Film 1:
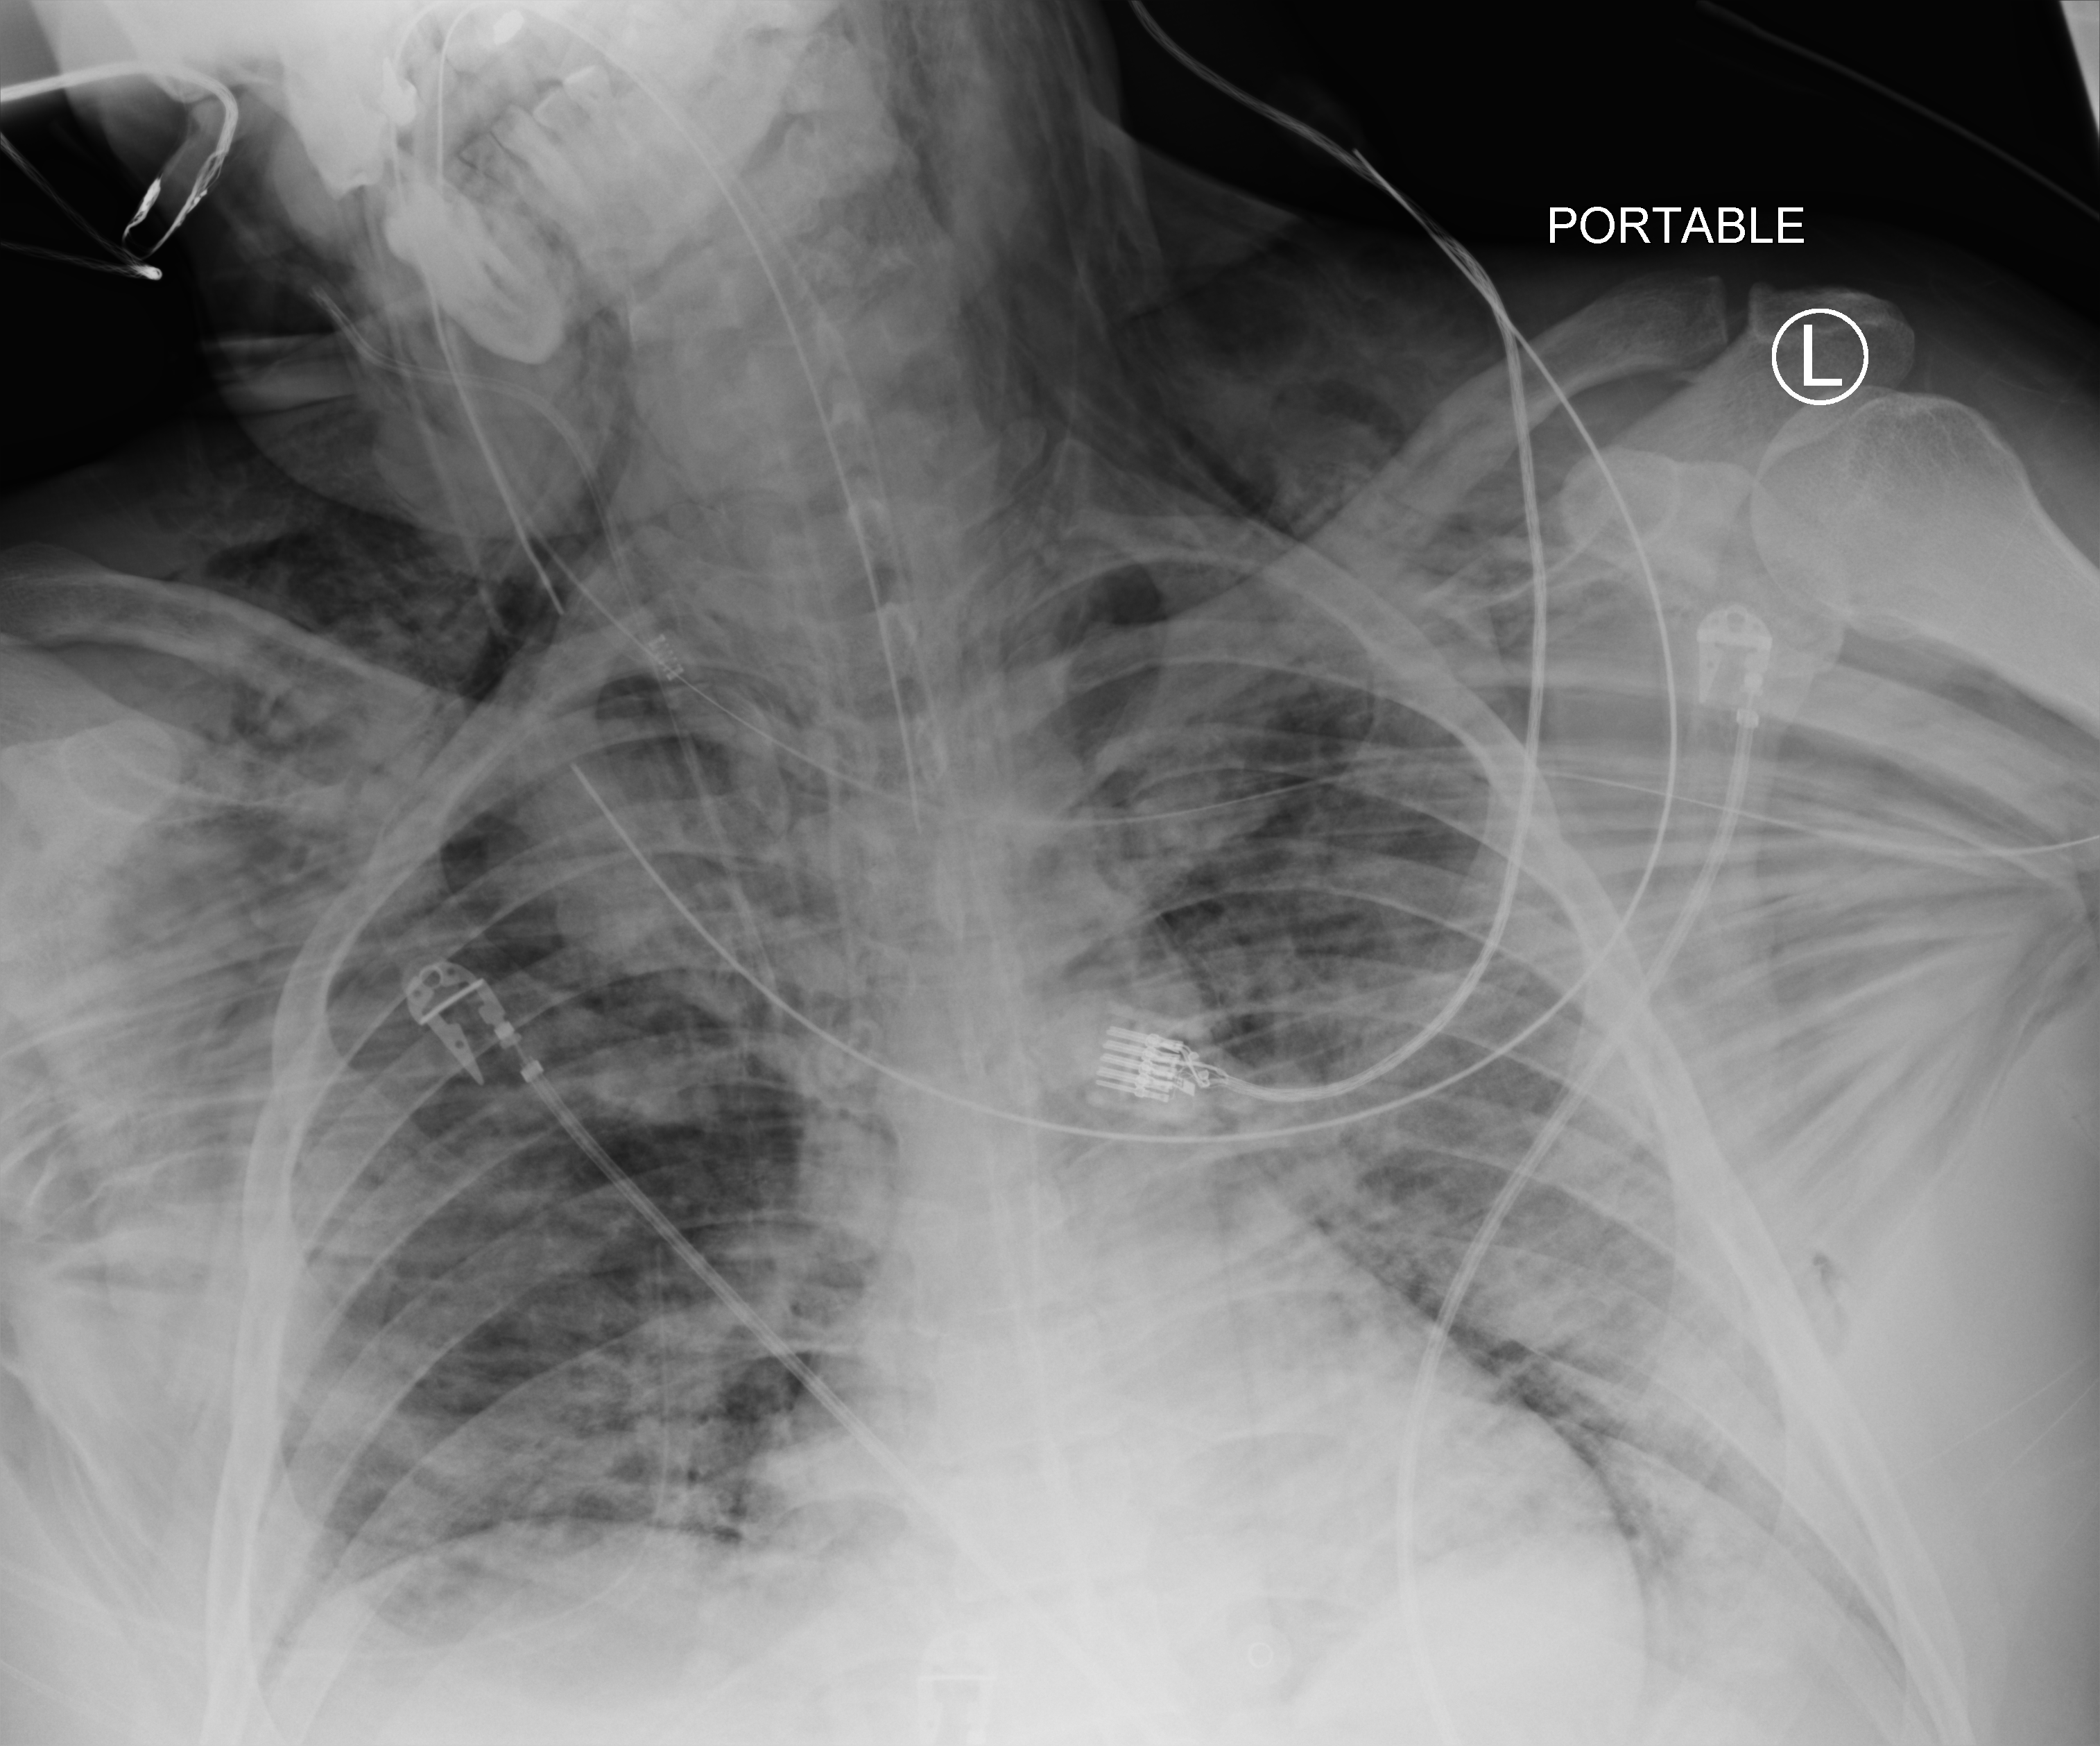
Frontal chest film.
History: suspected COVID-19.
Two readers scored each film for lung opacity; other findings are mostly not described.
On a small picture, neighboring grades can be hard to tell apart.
Right lung: one reader saw mixed opacity, mostly consolidation, involving over 75%; the other saw mixed opacity, mostly ground-glass, involving over 75%. Left lung: one reader saw mixed opacity, mostly consolidation, involving over 75%; the other saw mixed opacity, mostly ground-glass, involving over 75%.
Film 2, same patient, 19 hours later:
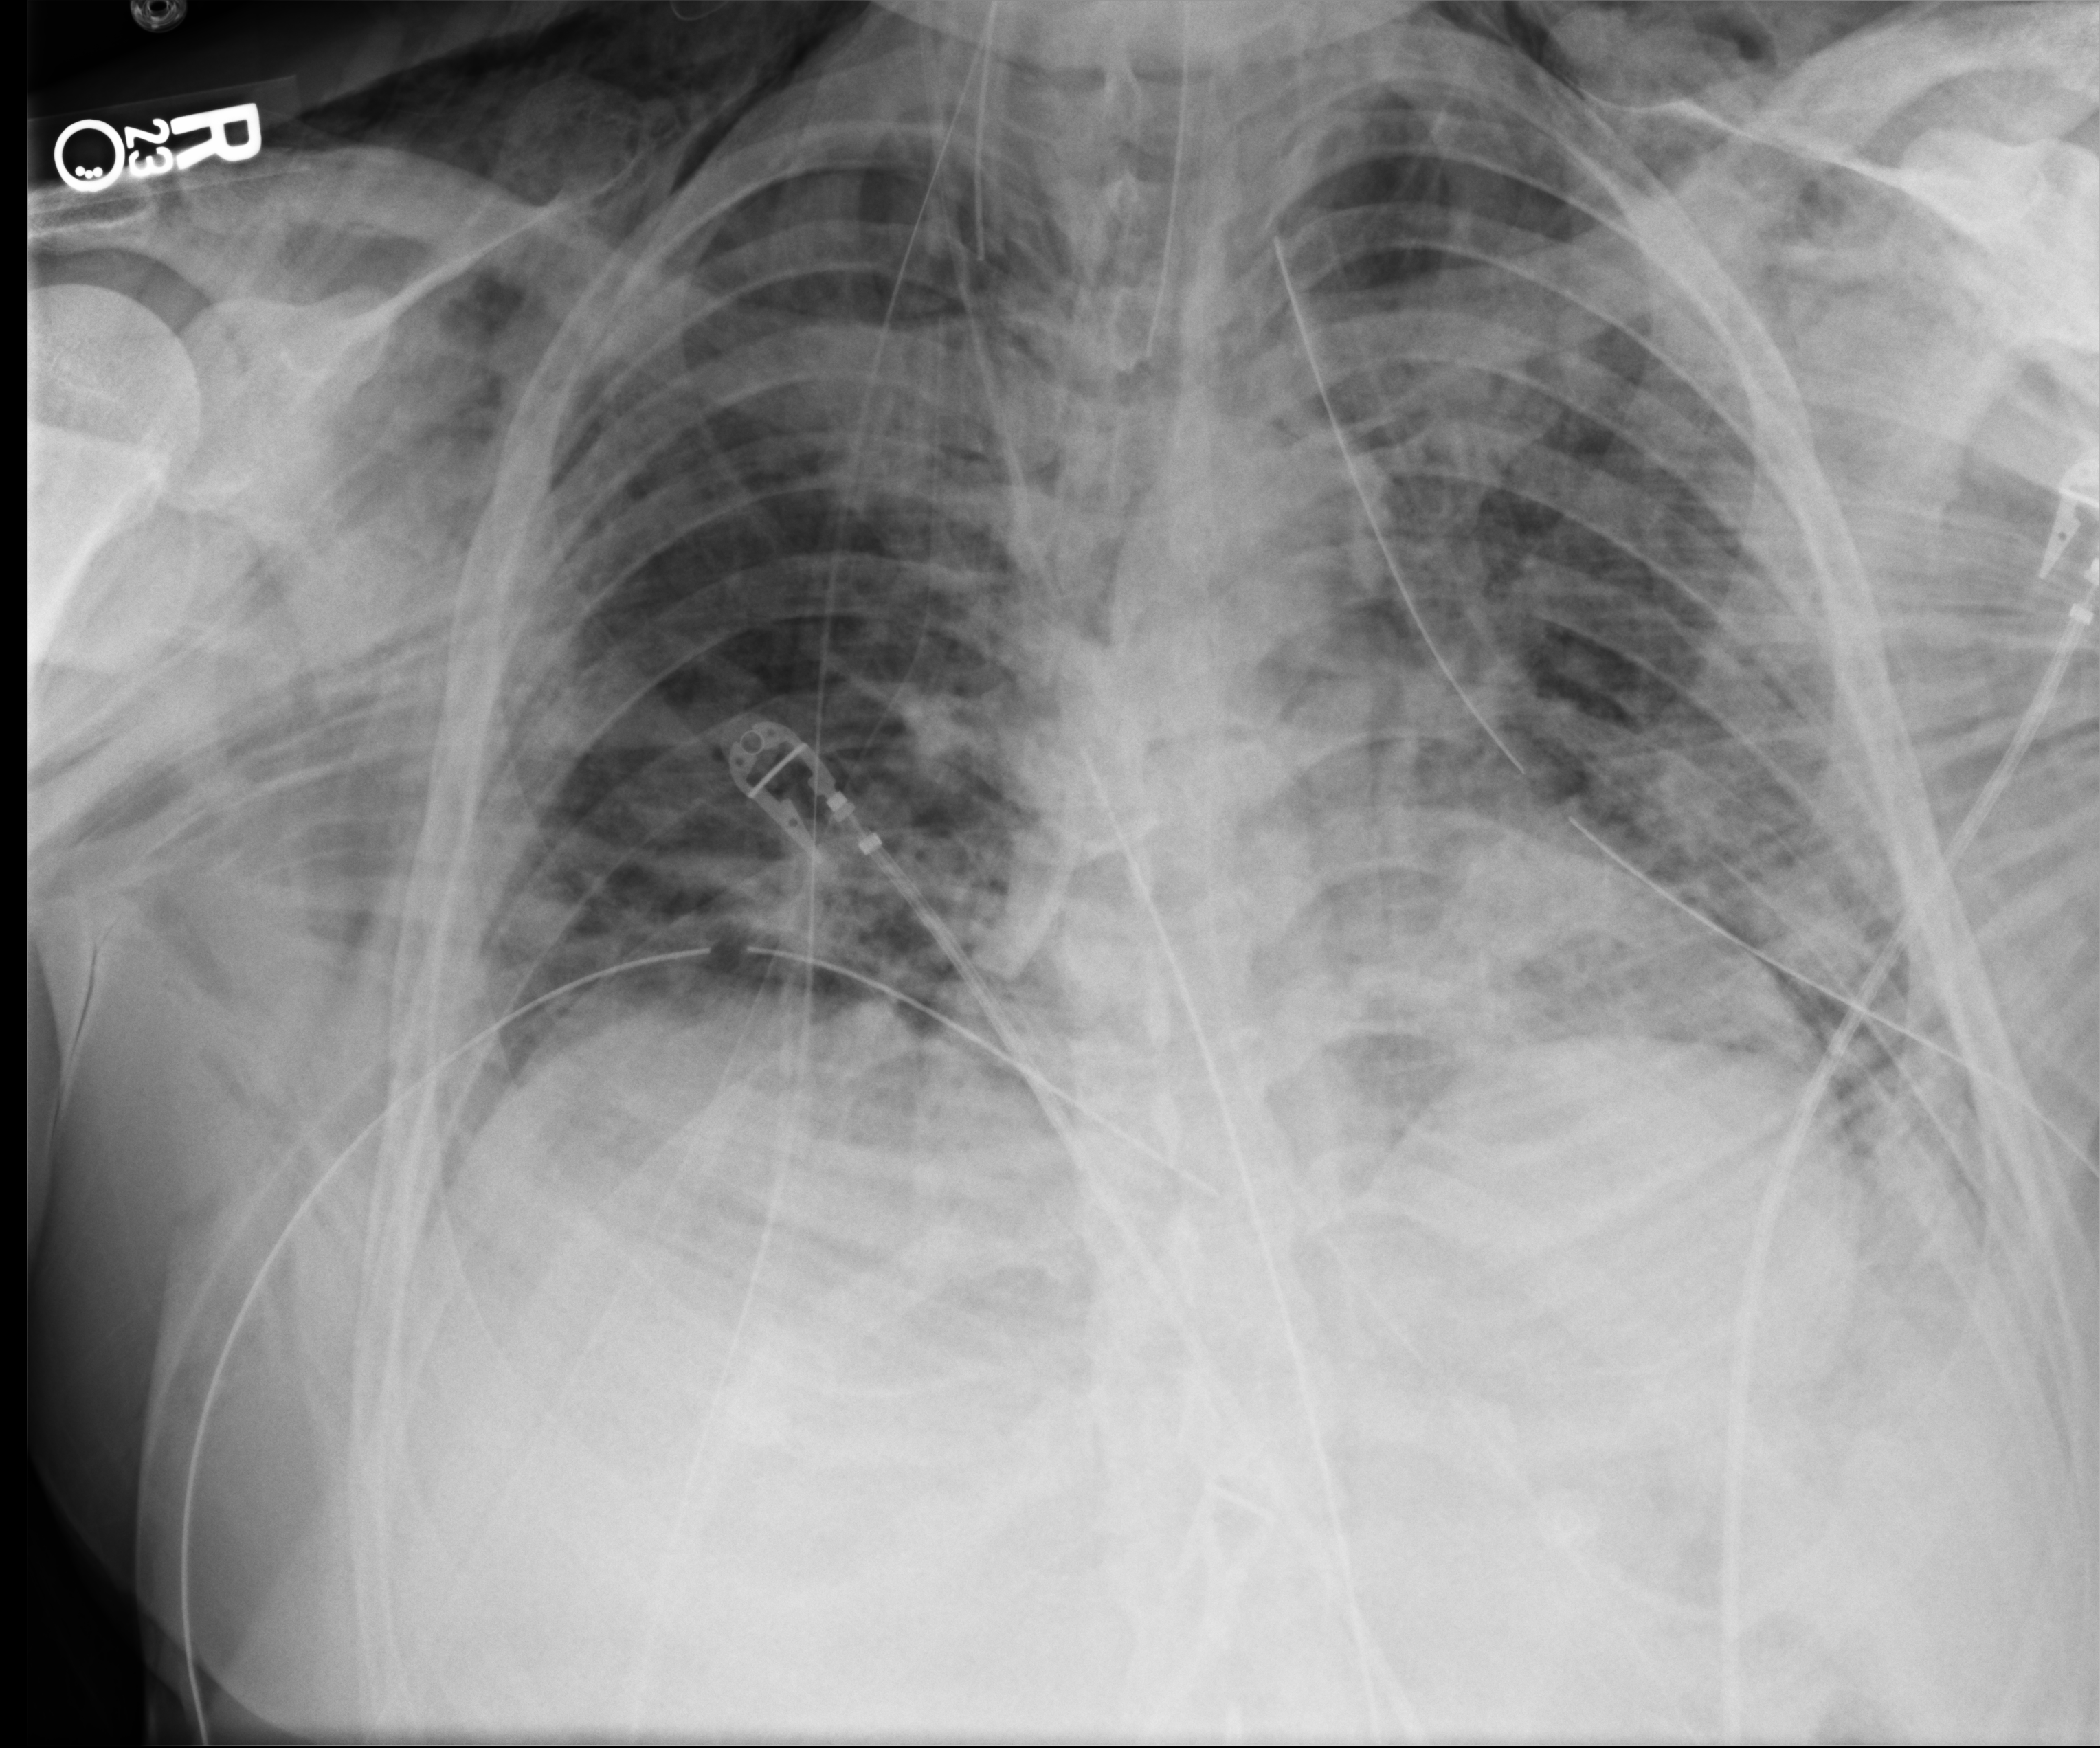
Right lung: one reader saw mixed opacity, mostly consolidation, involving 51–75%; the other saw mixed opacity, mostly ground-glass, involving over 75%. Left lung: one reader saw mixed opacity, mostly consolidation, involving 51–75%; the other saw mixed opacity, mostly ground-glass, involving over 75%.
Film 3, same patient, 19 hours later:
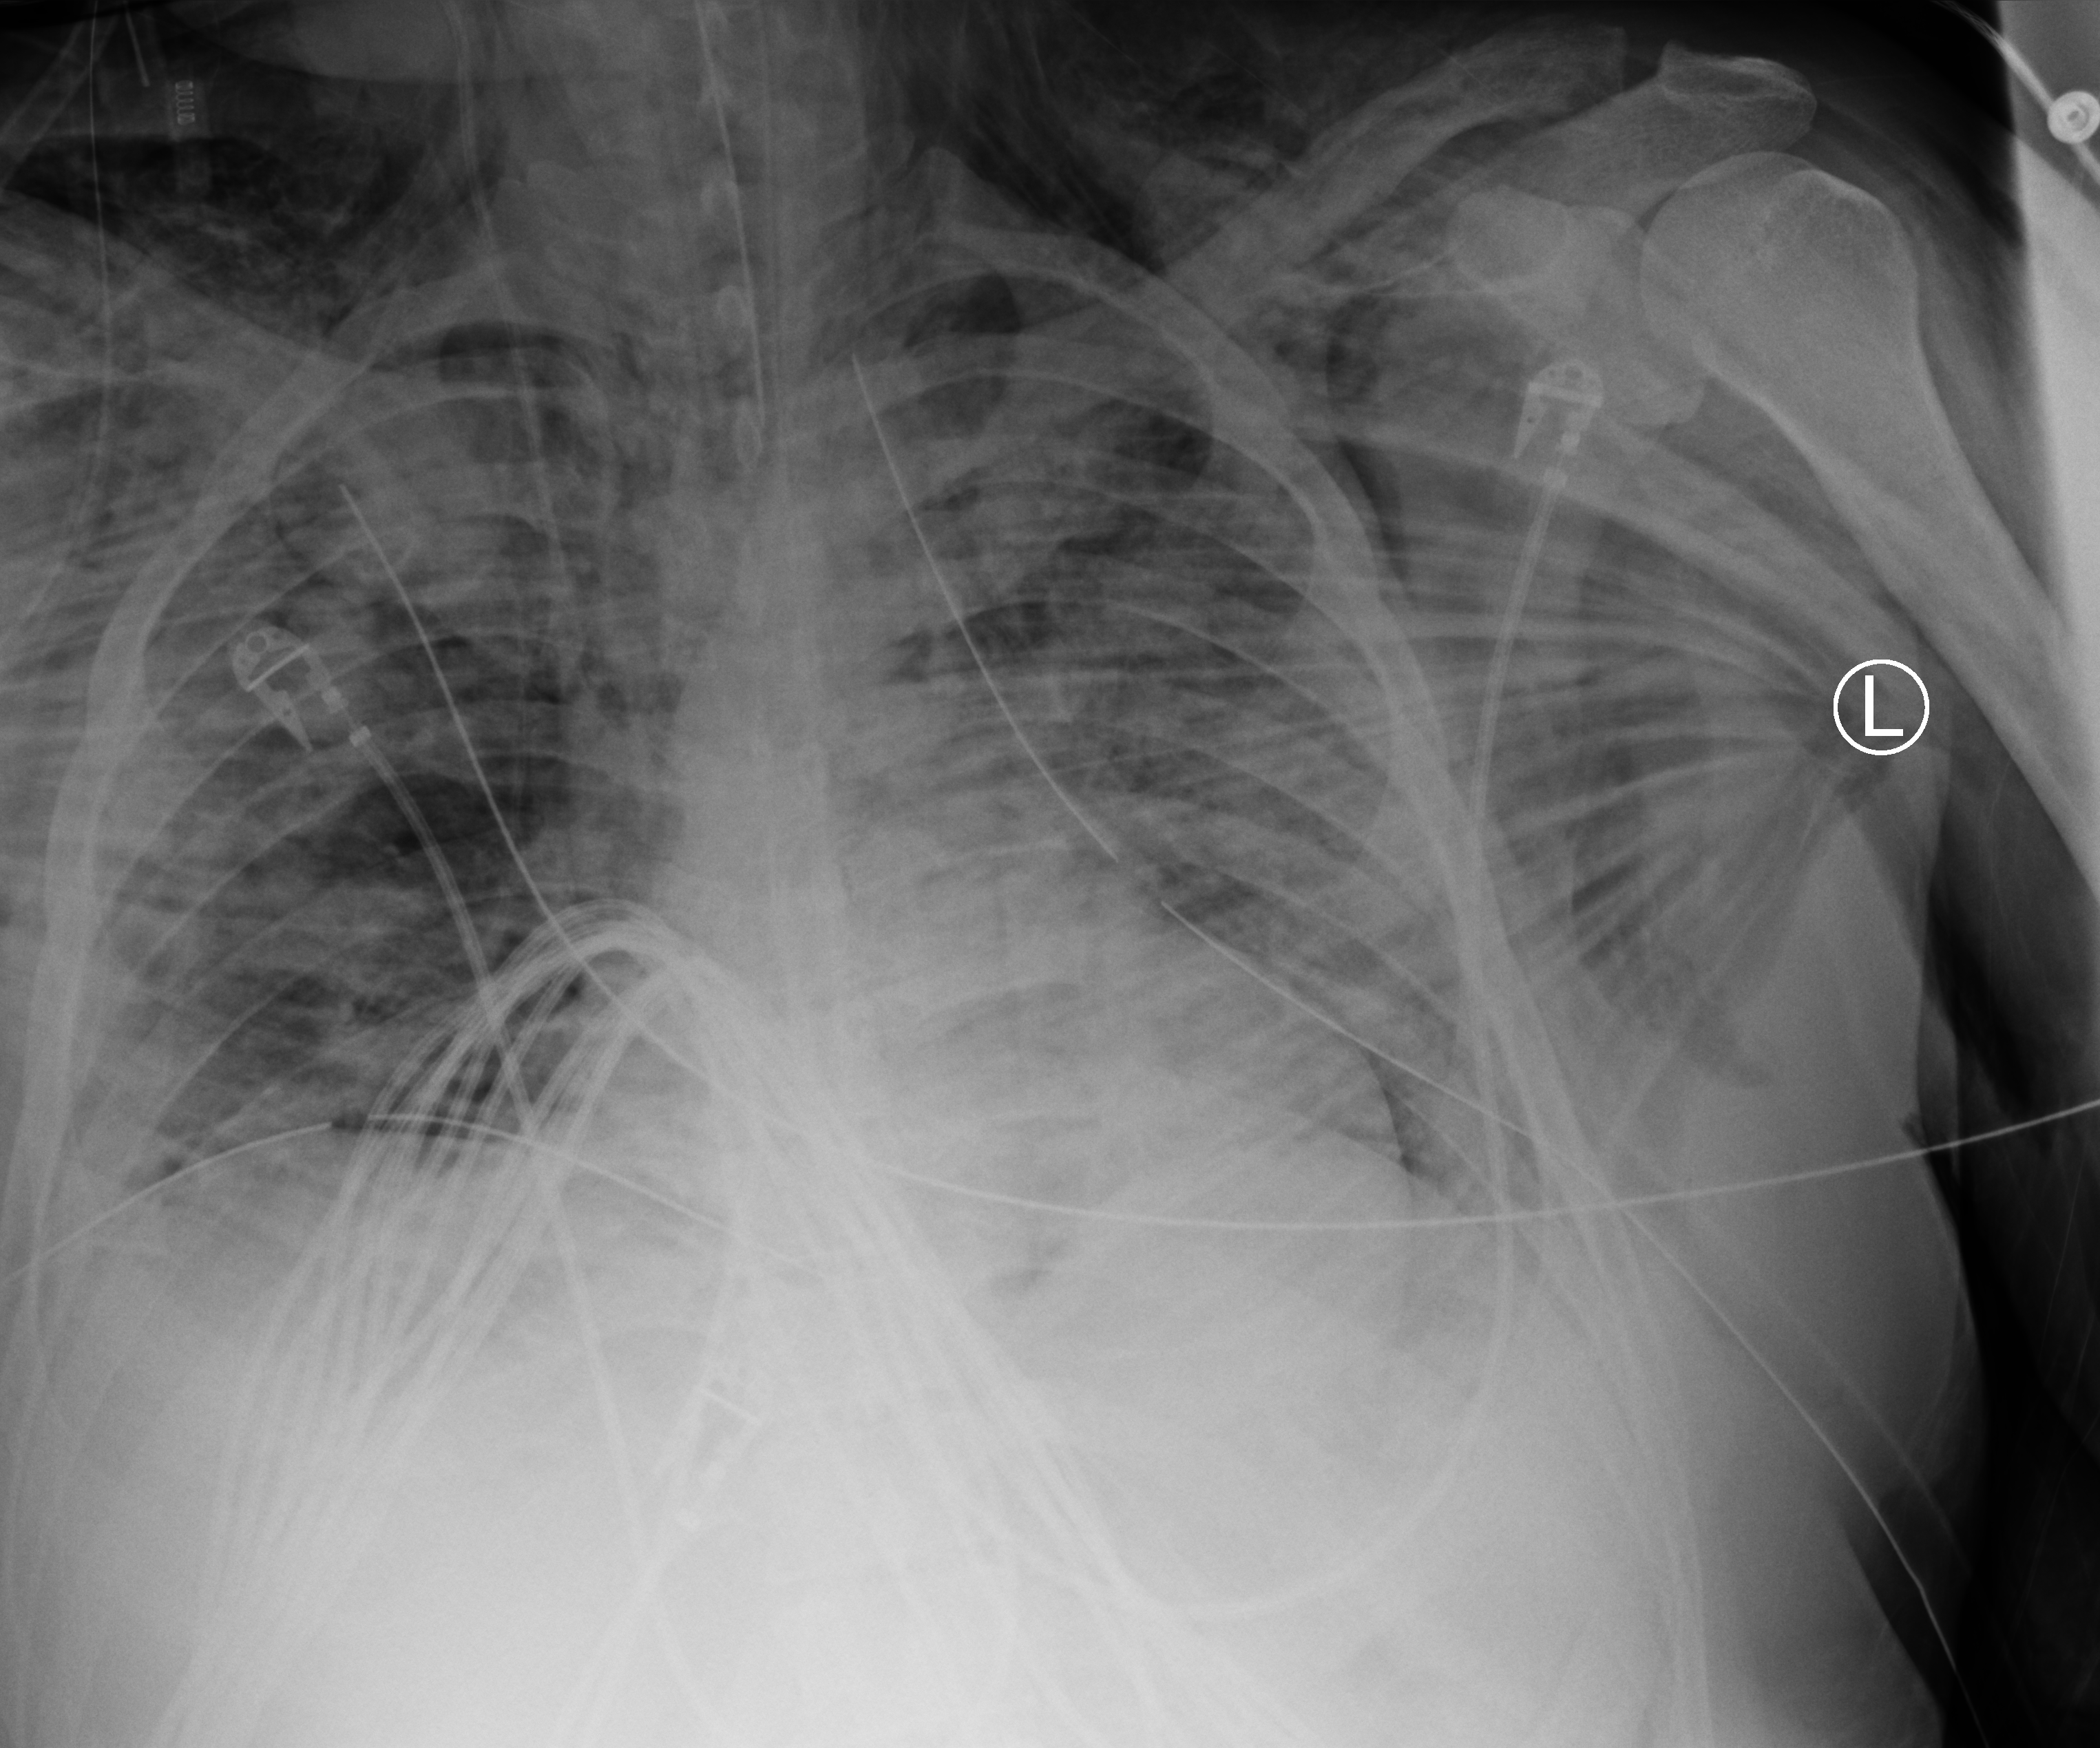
Right lung: one reader saw mixed opacity, mostly consolidation, involving 51–75%; the other saw mixed opacity, mostly ground-glass, involving over 75%. Left lung: one reader saw mixed opacity, mostly consolidation, involving 51–75%; the other saw mixed opacity, mostly ground-glass, involving over 75%.
From the first film to the last, mean total extent fell from 8 to 7 of 8.